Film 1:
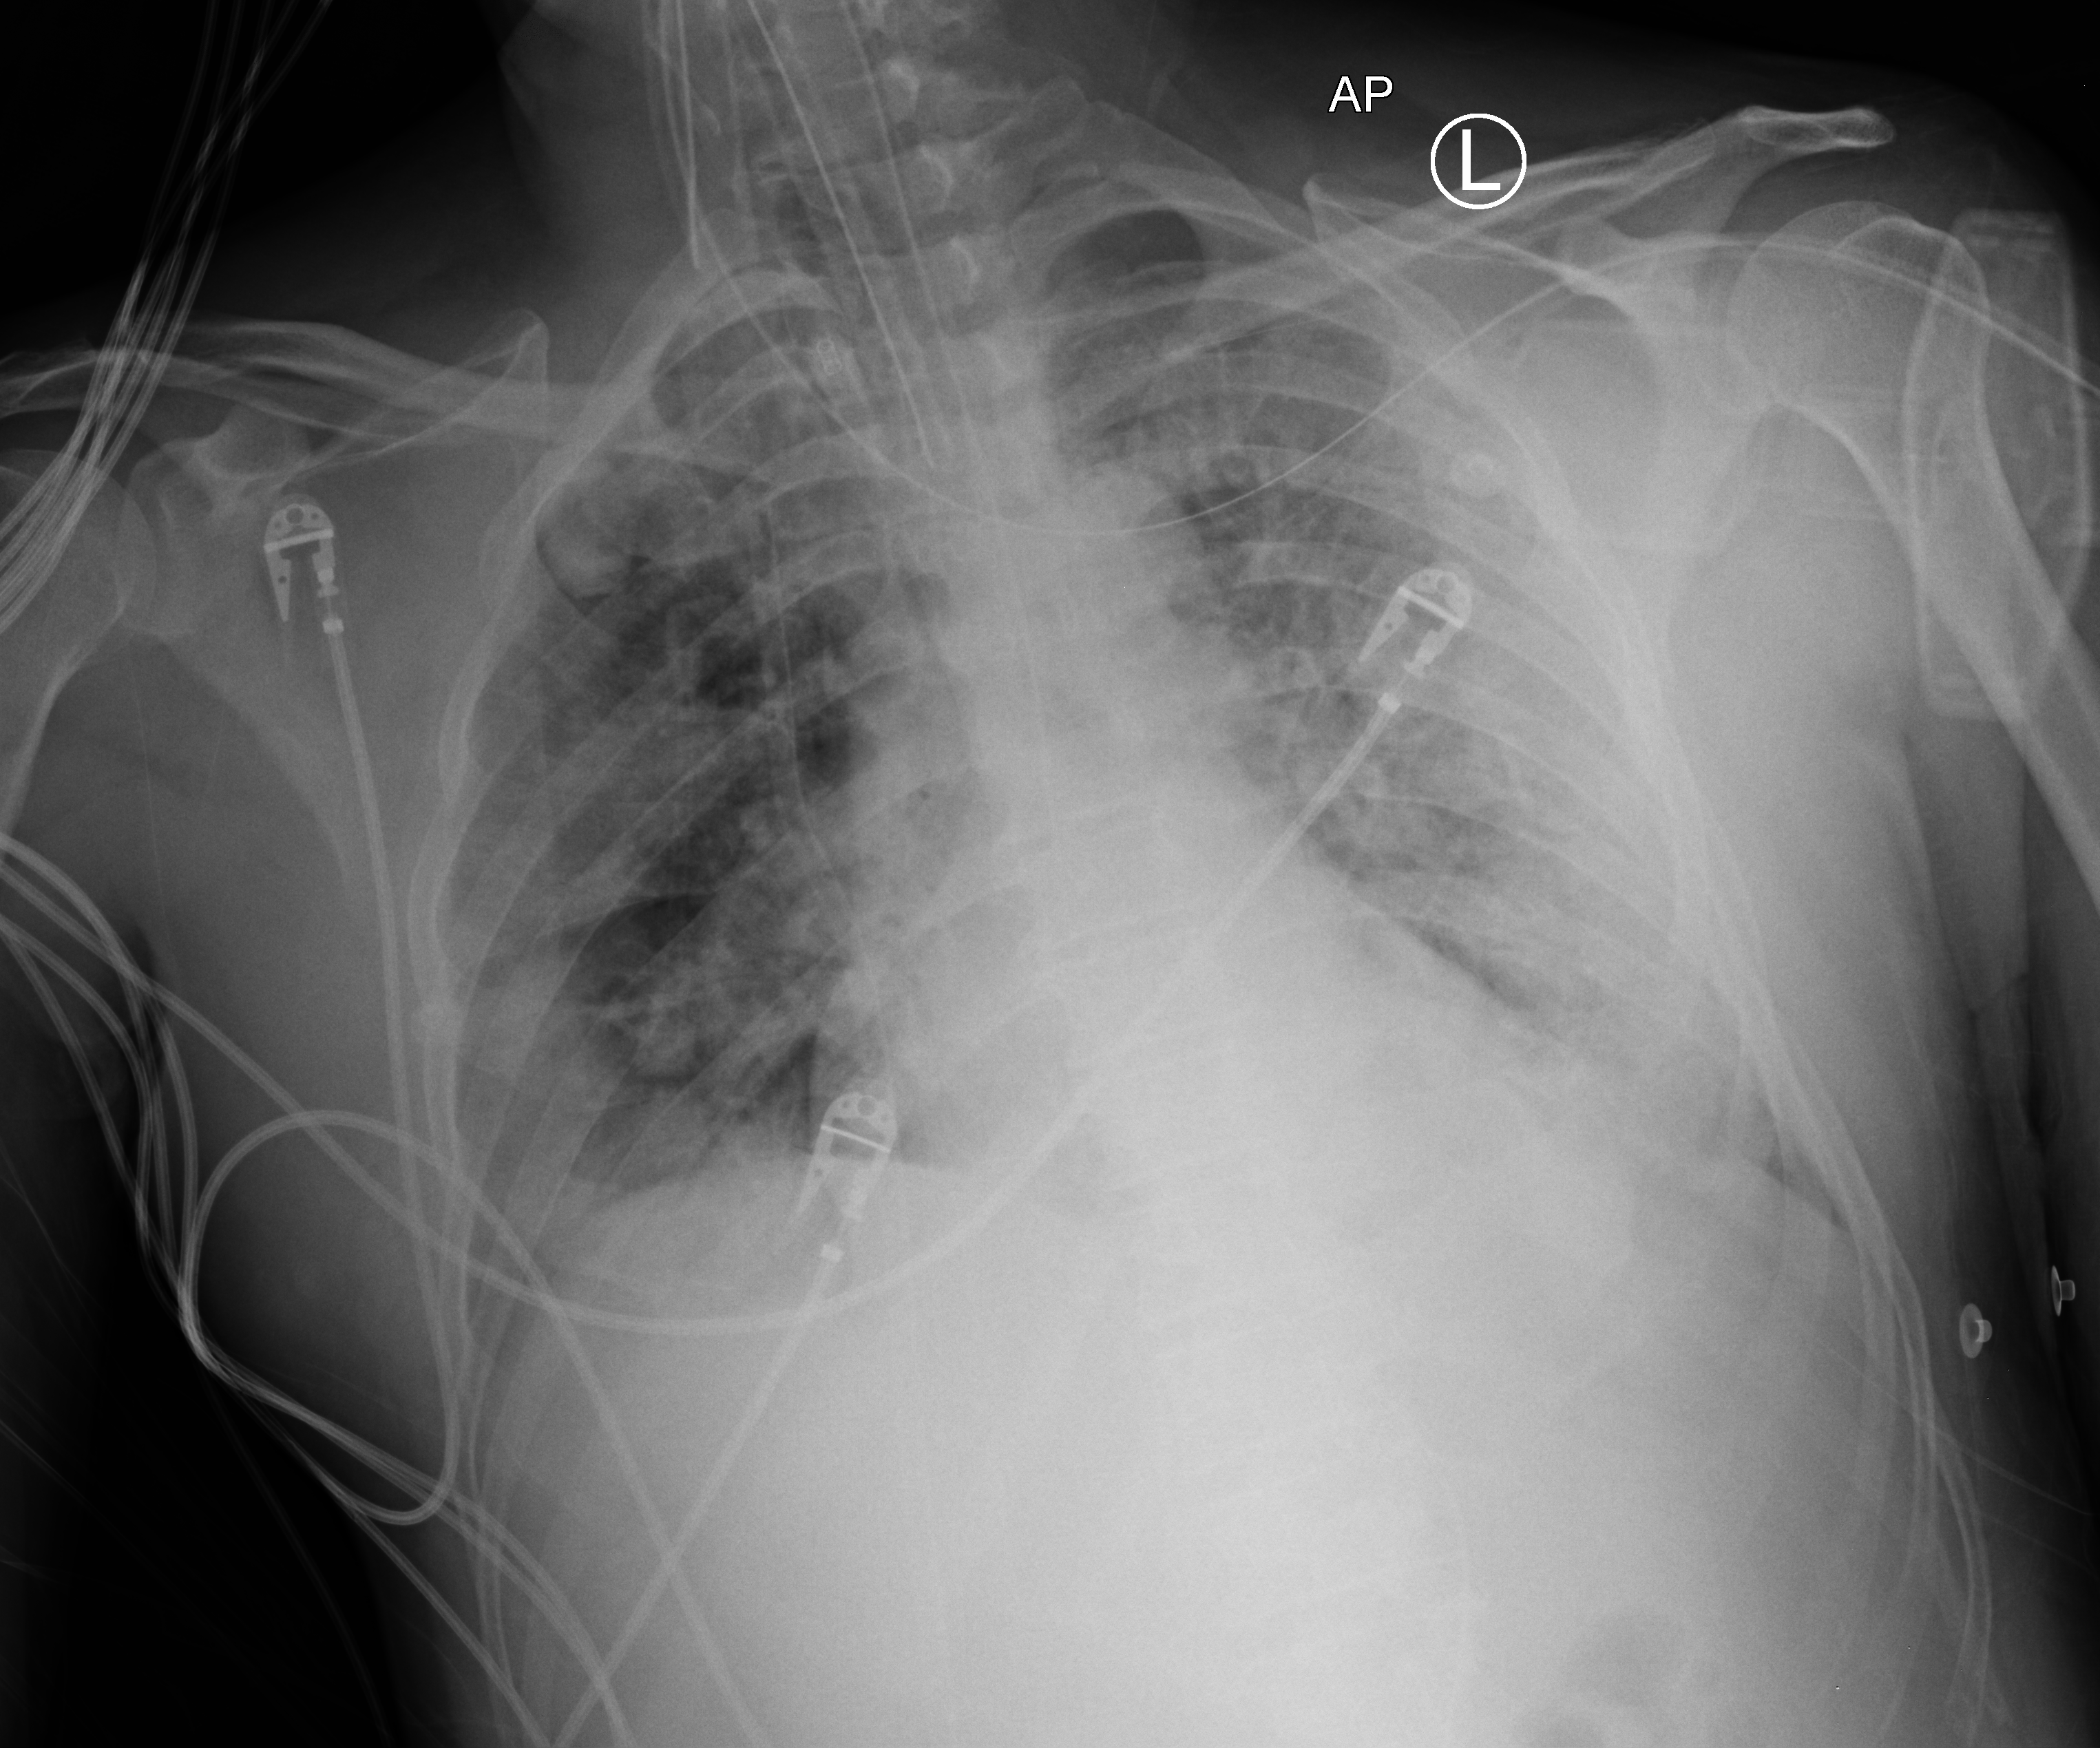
Frontal chest film.
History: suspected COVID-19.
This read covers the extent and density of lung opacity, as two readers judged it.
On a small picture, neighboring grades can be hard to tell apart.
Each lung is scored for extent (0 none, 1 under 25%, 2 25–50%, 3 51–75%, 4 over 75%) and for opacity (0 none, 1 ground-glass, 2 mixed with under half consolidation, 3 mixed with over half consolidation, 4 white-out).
Reader 1: extent right 3, left 3 (total 6); opacity right 2, left 2 (total 4).
Reader 2: extent right 4, left 4 (total 8); opacity right 1, left 2 (total 3).
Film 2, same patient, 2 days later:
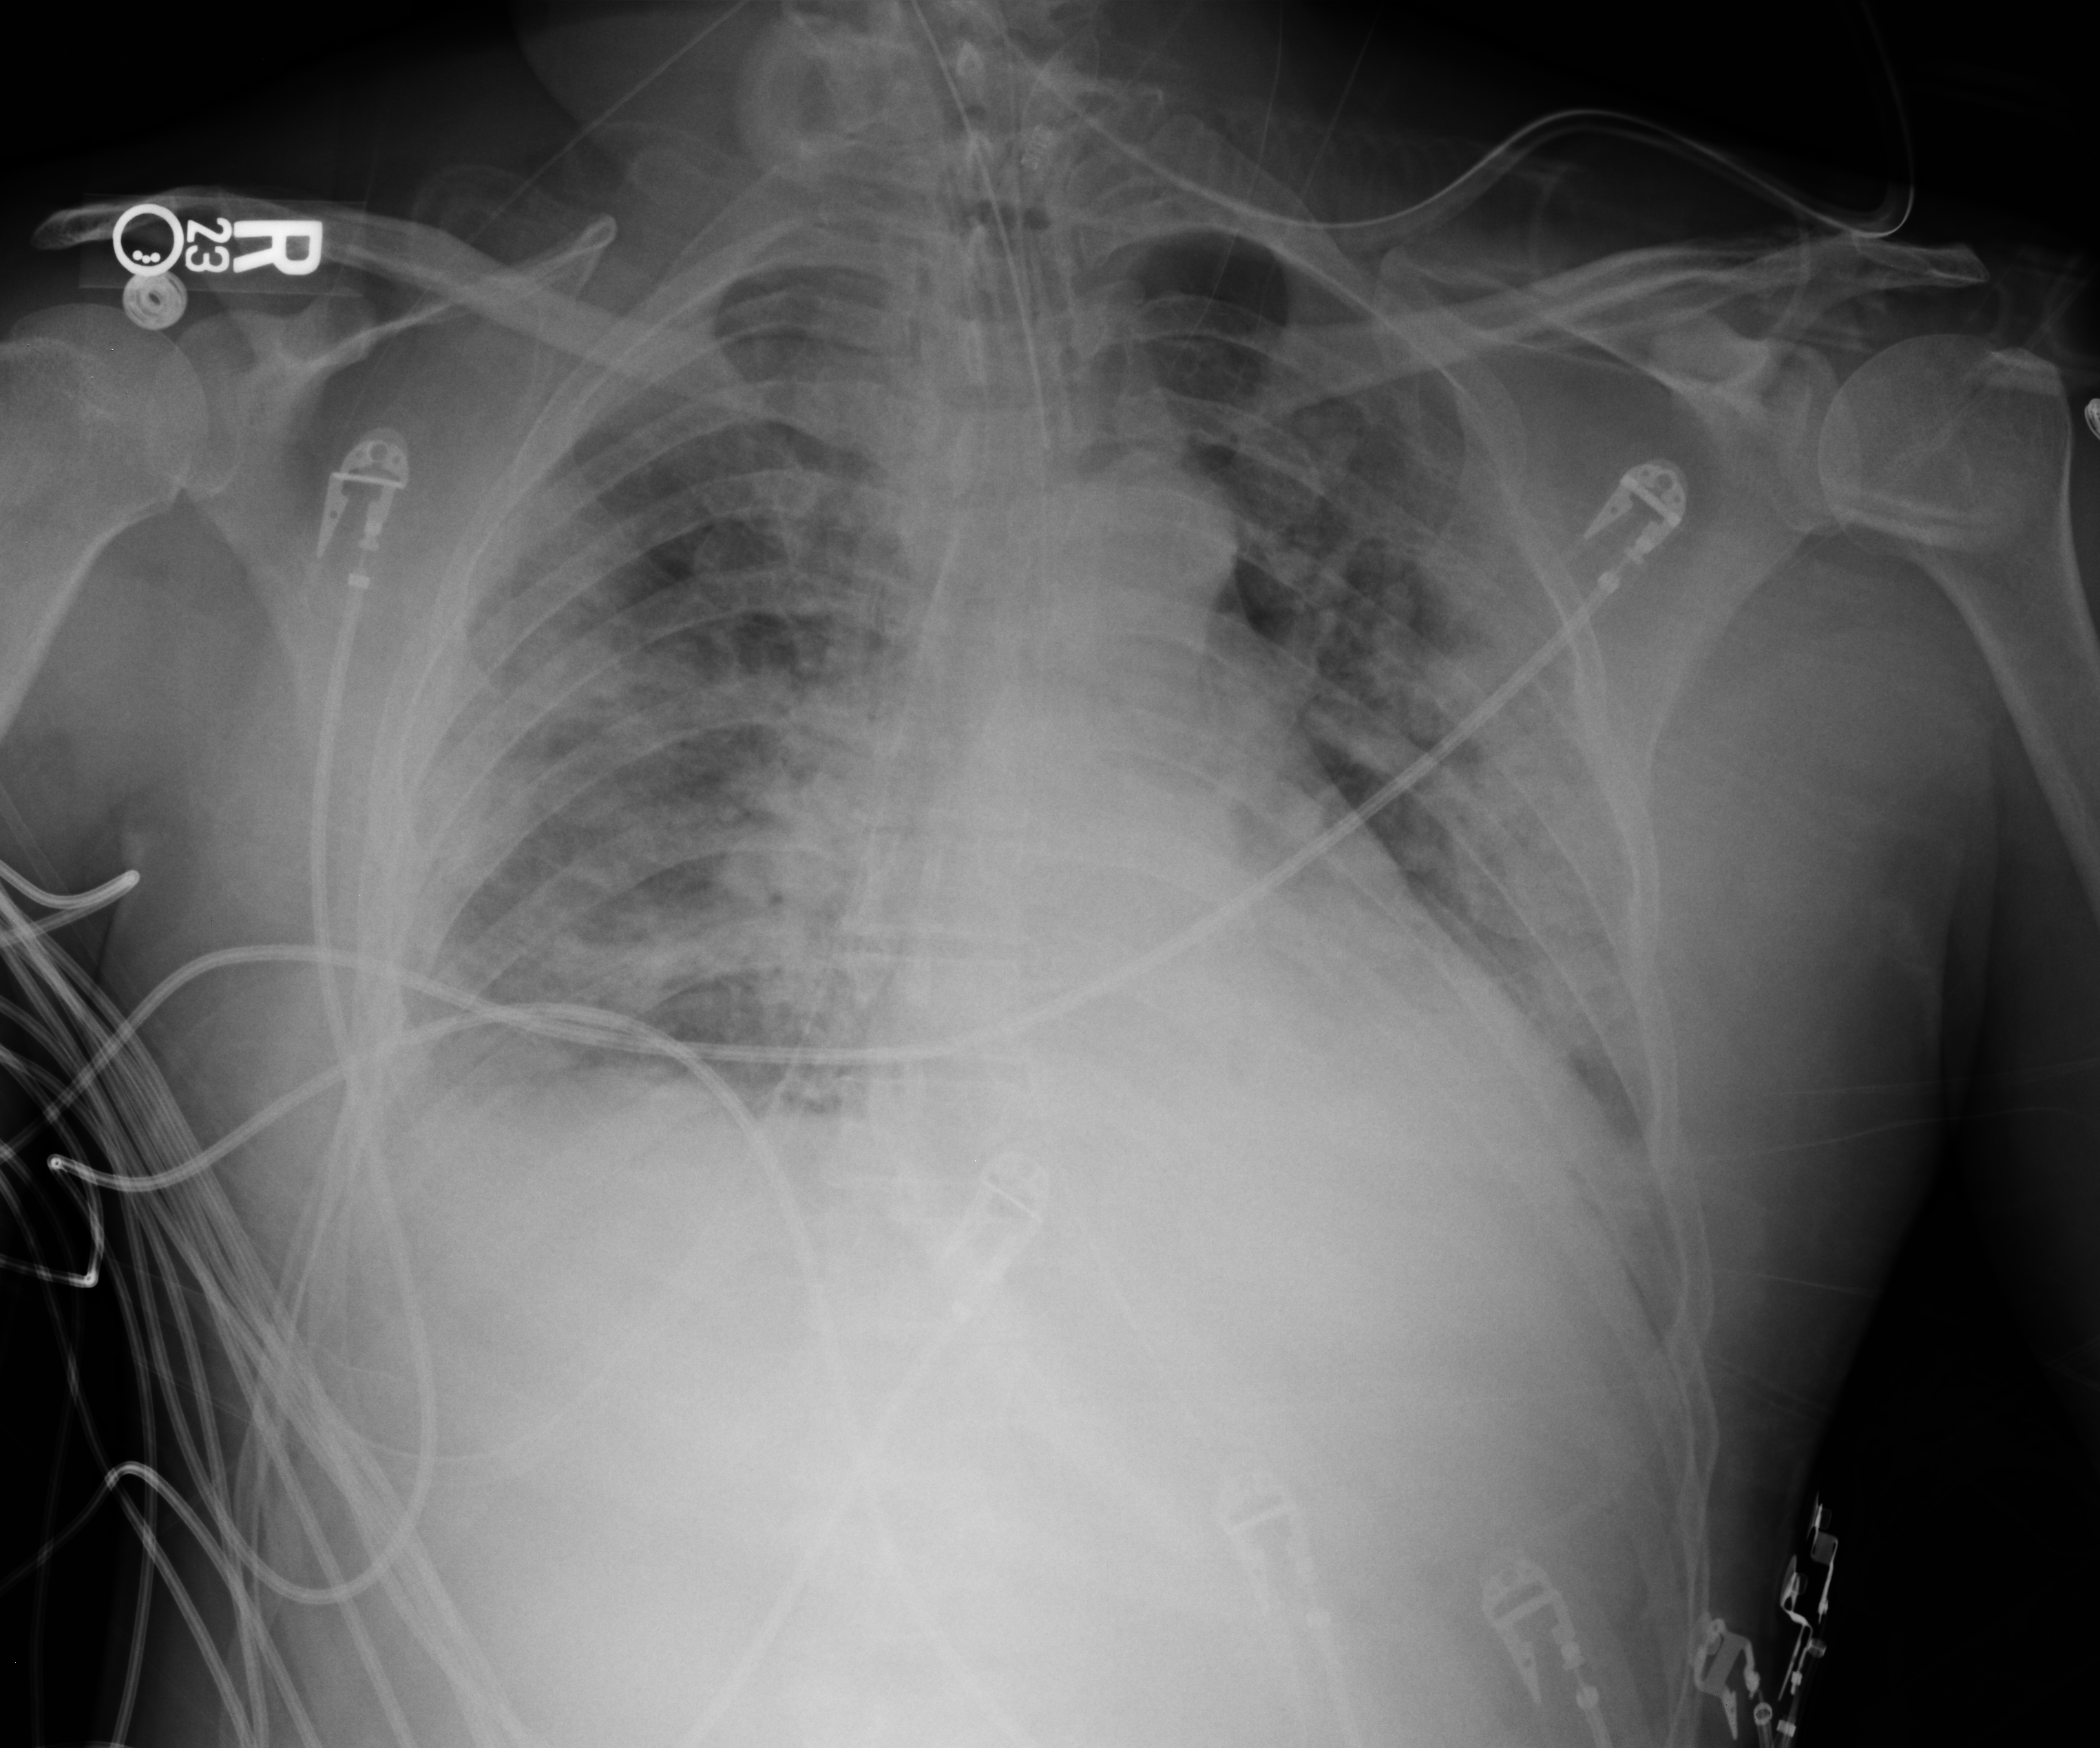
Reader 1: extent right 3, left 3 (total 6); opacity right 2, left 2 (total 4).
Reader 2: extent right 4, left 4 (total 8); opacity right 2, left 2 (total 4).
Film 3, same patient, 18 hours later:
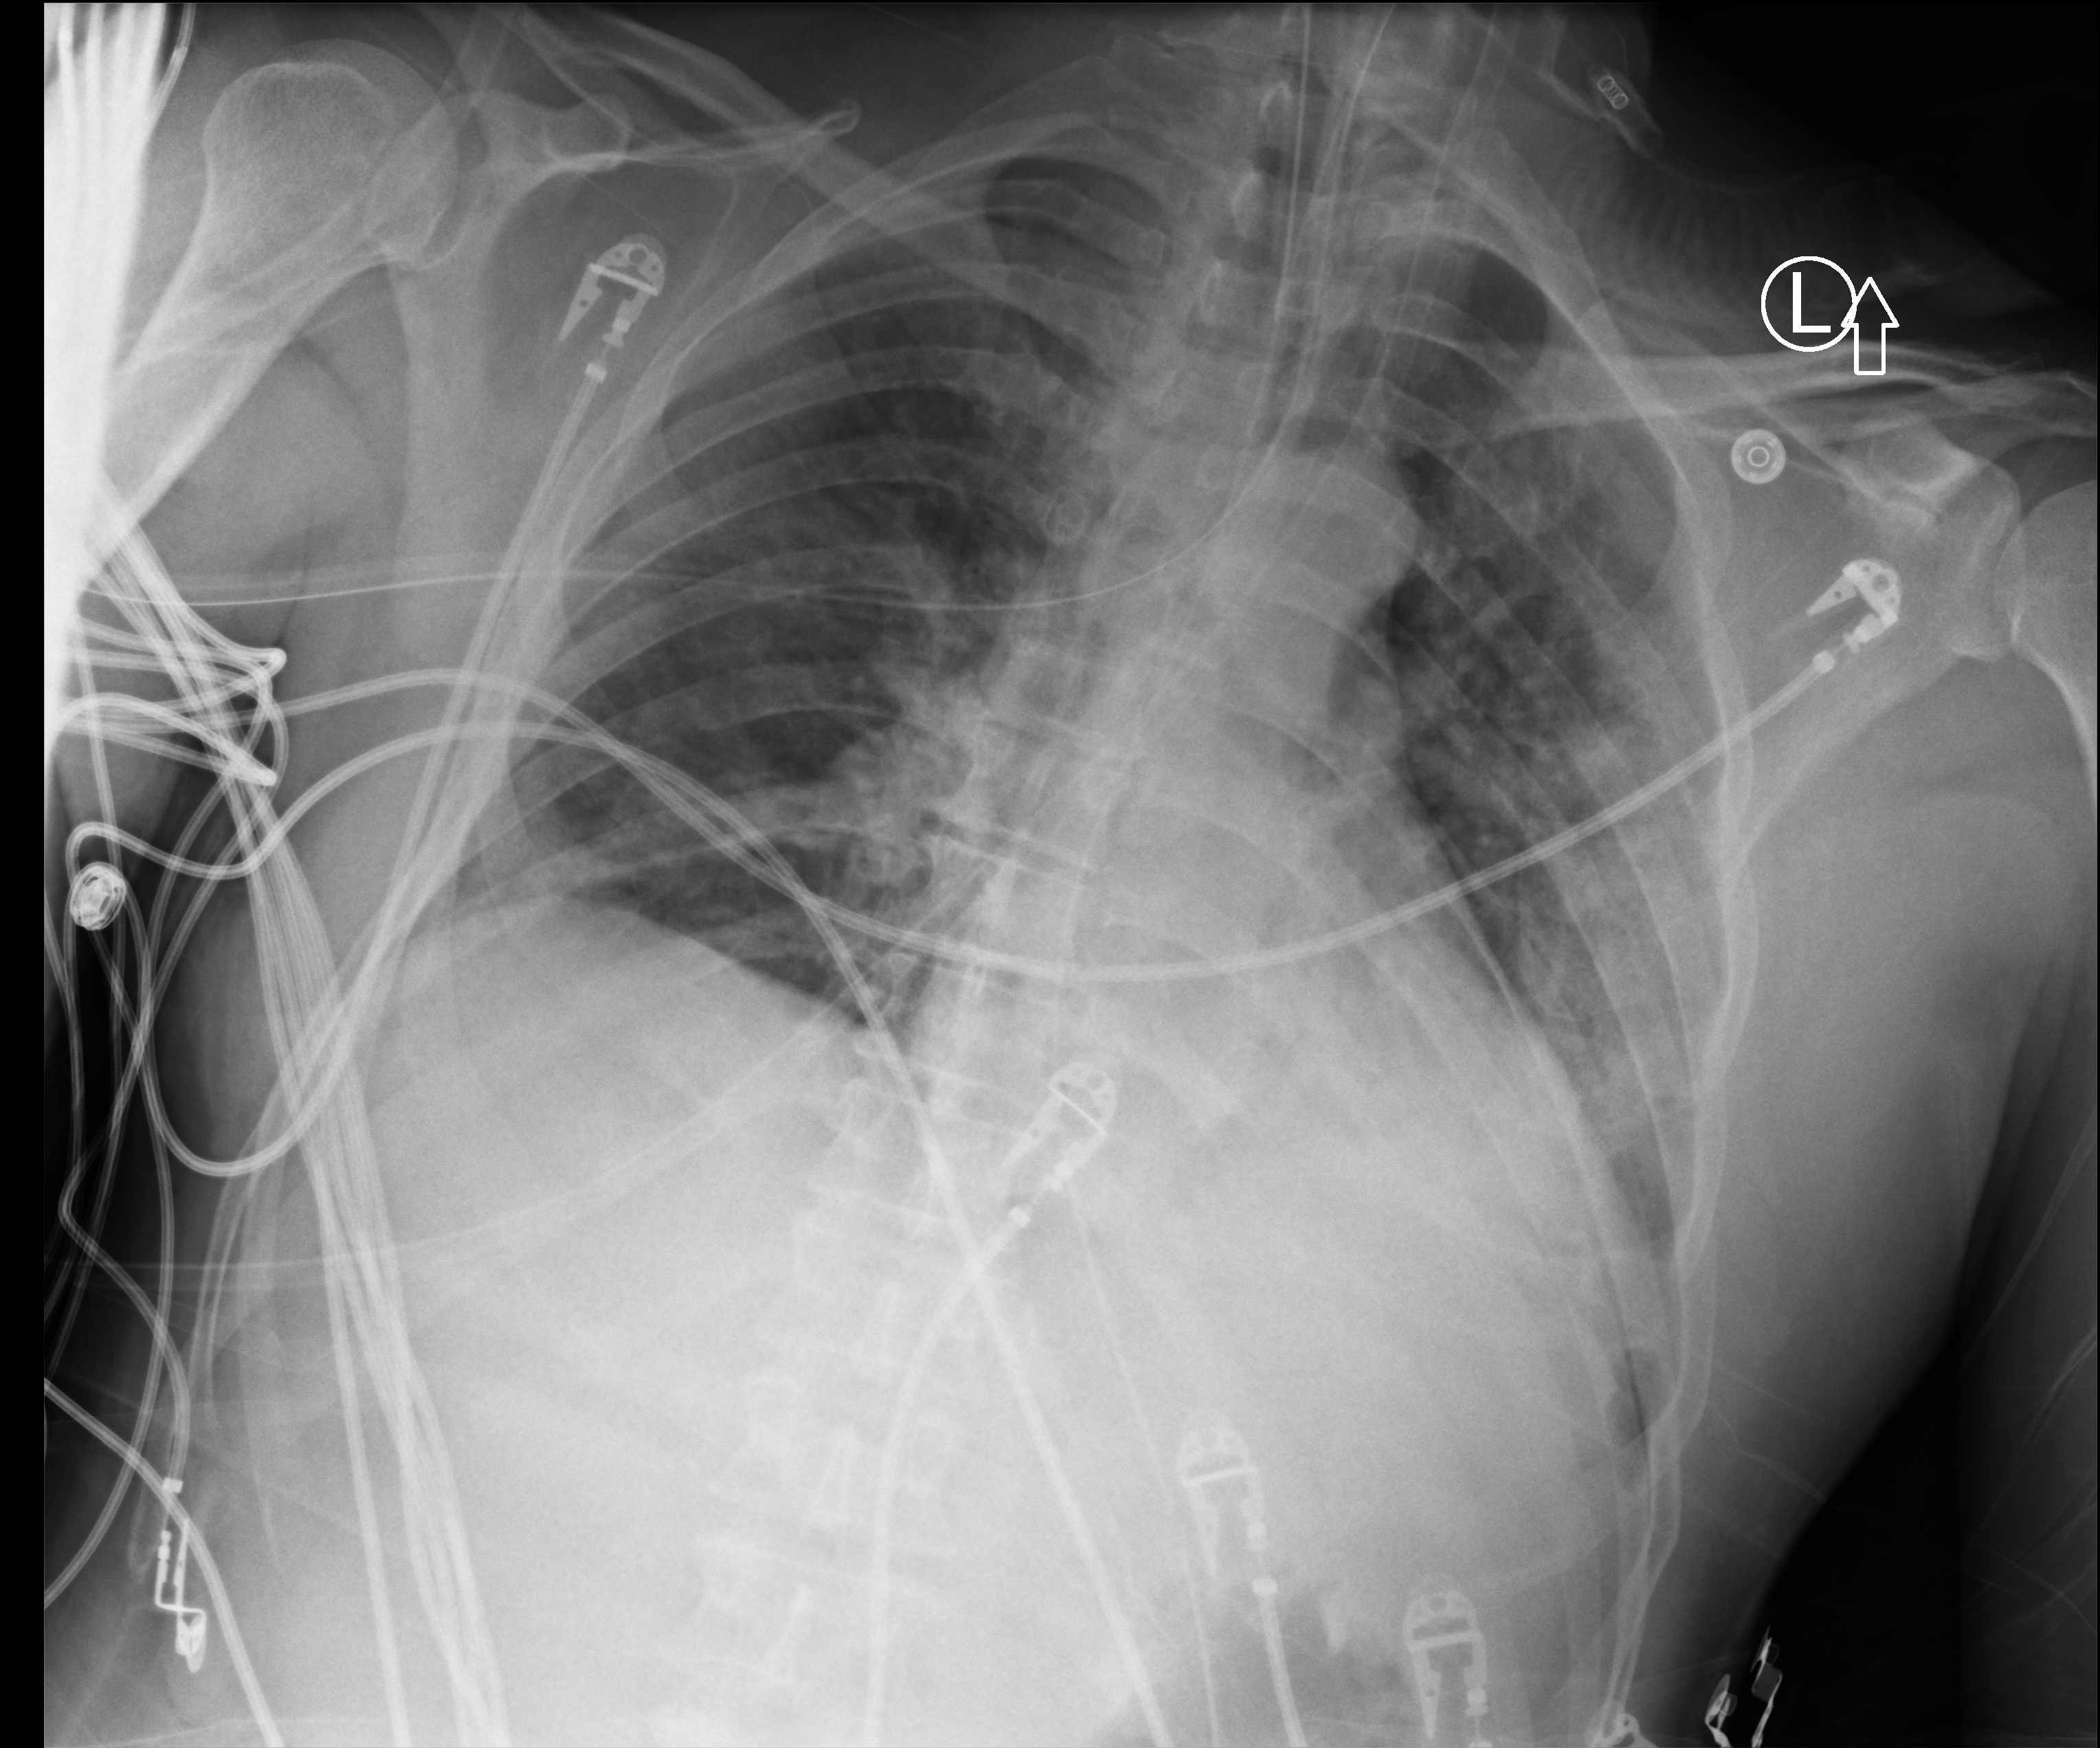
Reader 1: extent right 2, left 2 (total 4); opacity right 1, left 2 (total 3).
Reader 2: extent right 0, left 3 (total 3); opacity right 0, left 2 (total 2).
Mean total extent fell from 7 of 8 on the first film to 3.5 on the last.